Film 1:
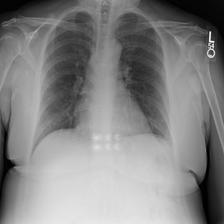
Chest X-ray, frontal view.
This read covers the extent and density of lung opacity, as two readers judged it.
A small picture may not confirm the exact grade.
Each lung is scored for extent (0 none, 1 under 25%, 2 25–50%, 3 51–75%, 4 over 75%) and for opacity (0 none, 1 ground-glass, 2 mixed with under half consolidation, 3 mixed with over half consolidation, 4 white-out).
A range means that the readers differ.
Right lung extent 0, opacity 0; left lung extent 0, opacity 0. Mean totals: extent 0 of 8, opacity 0 of 8.
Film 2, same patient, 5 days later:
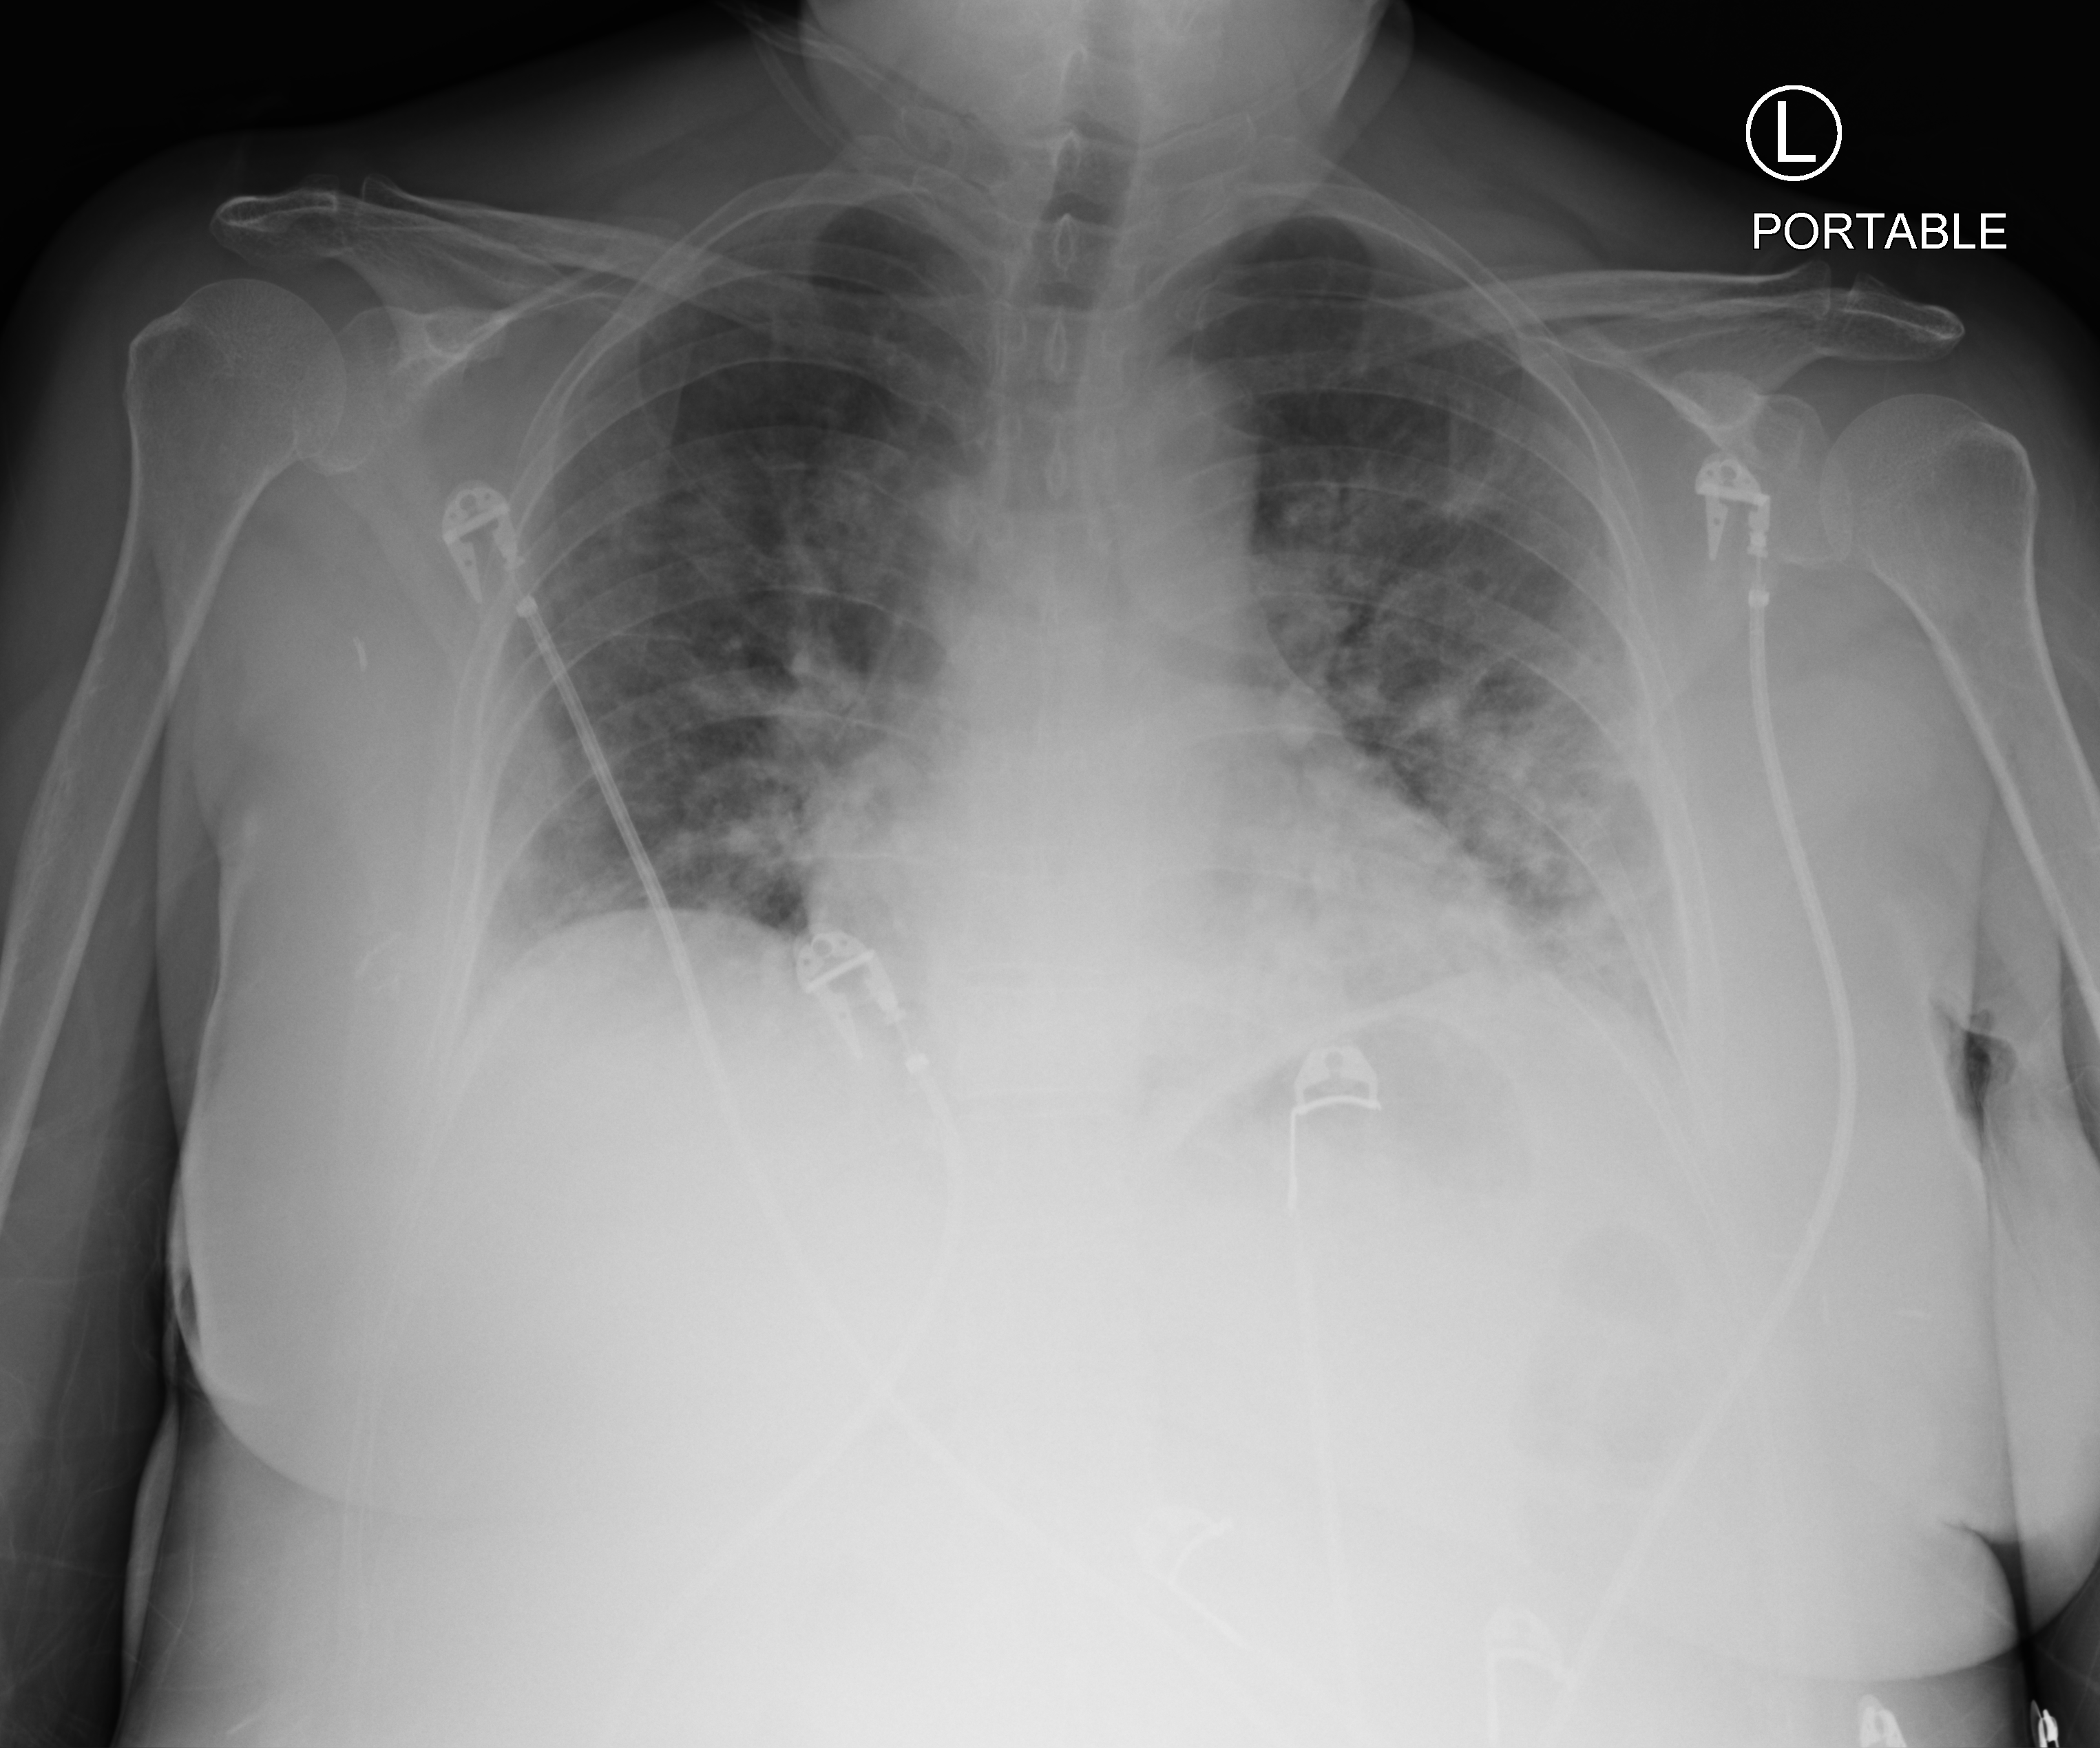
Right lung extent 2–3, opacity 1–2; left lung extent 3, opacity 1–2. Mean totals: extent 5.5 of 8, opacity 3 of 8.
Mean total extent rose from 0 of 8 on the first film to 5.5 on the last.